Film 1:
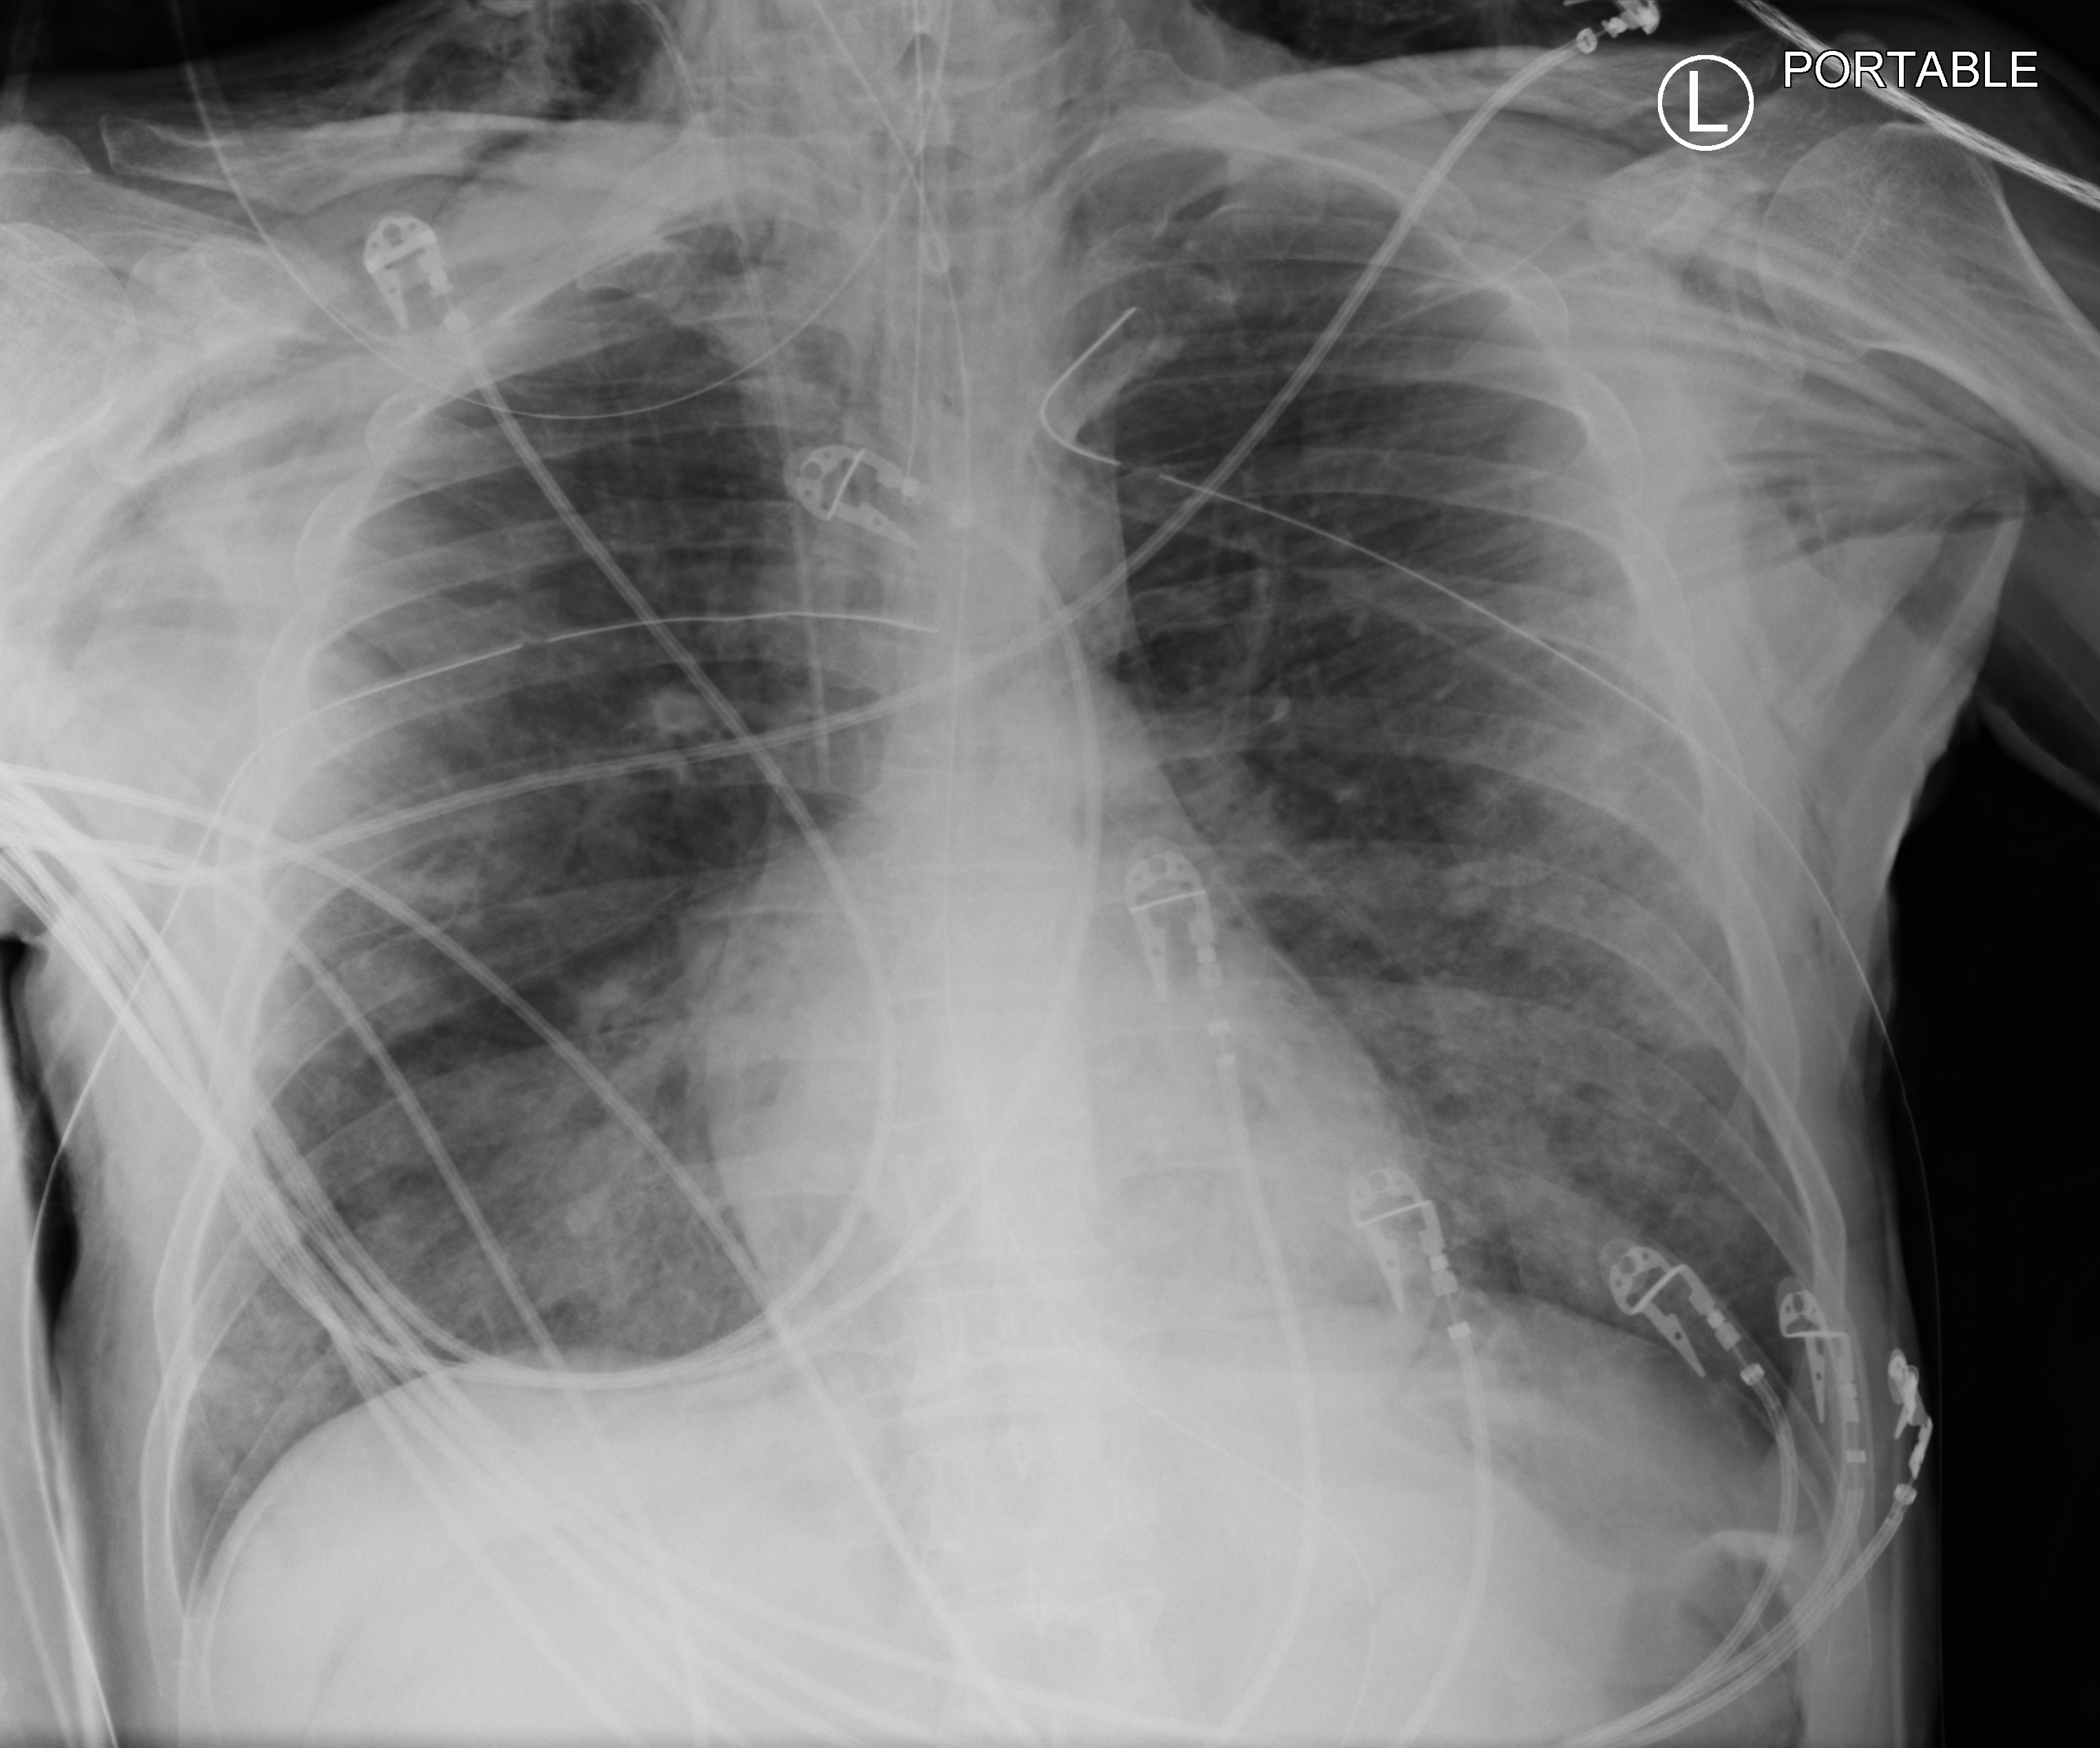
Frontal chest film.
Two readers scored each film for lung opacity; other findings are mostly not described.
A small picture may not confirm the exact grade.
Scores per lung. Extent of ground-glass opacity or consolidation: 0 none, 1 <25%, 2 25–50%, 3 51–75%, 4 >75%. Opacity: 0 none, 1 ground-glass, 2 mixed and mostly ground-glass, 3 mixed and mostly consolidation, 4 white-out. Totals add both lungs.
Reader 1: extent right 2, left 2 (total 4); opacity right 1, left 2 (total 3).
Reader 2: extent right 2, left 2 (total 4); opacity right 2, left 2 (total 4).
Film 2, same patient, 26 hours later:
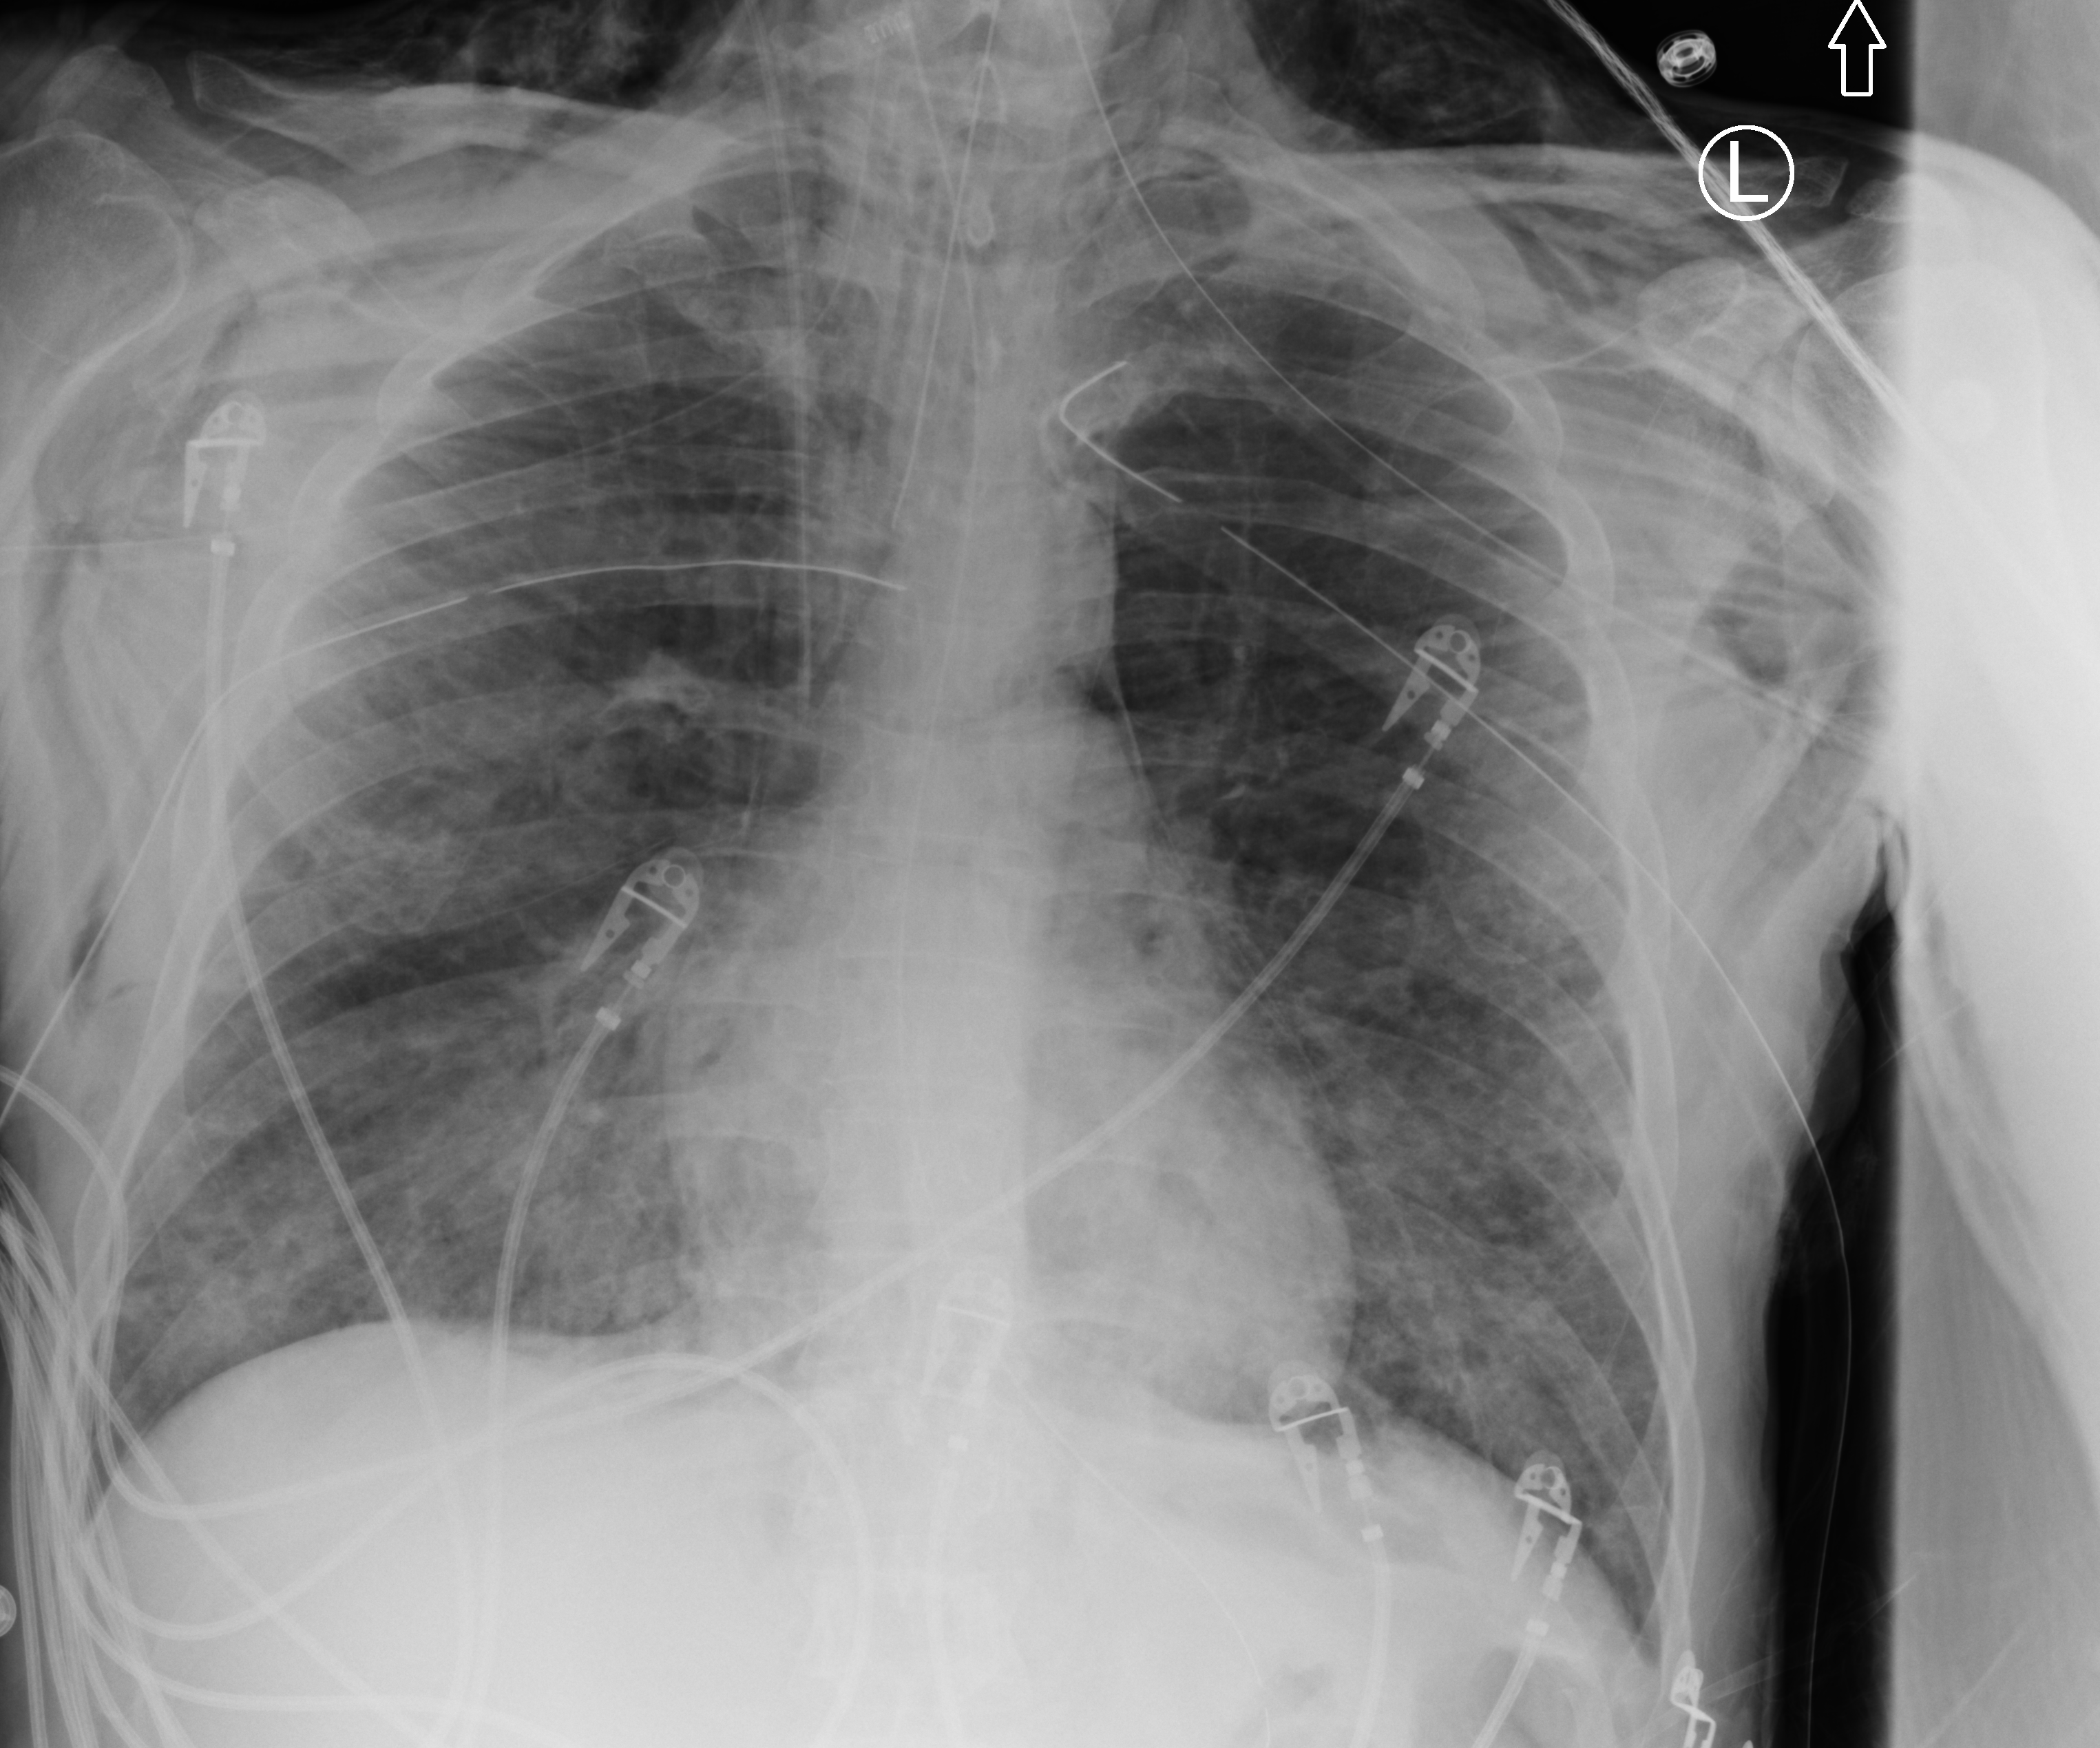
Reader 1: extent right 3, left 3 (total 6); opacity right 1, left 2 (total 3).
Reader 2: extent right 2, left 2 (total 4); opacity right 1, left 2 (total 3).
Mean total extent rose from 4 of 8 on the first film to 5 on the last.